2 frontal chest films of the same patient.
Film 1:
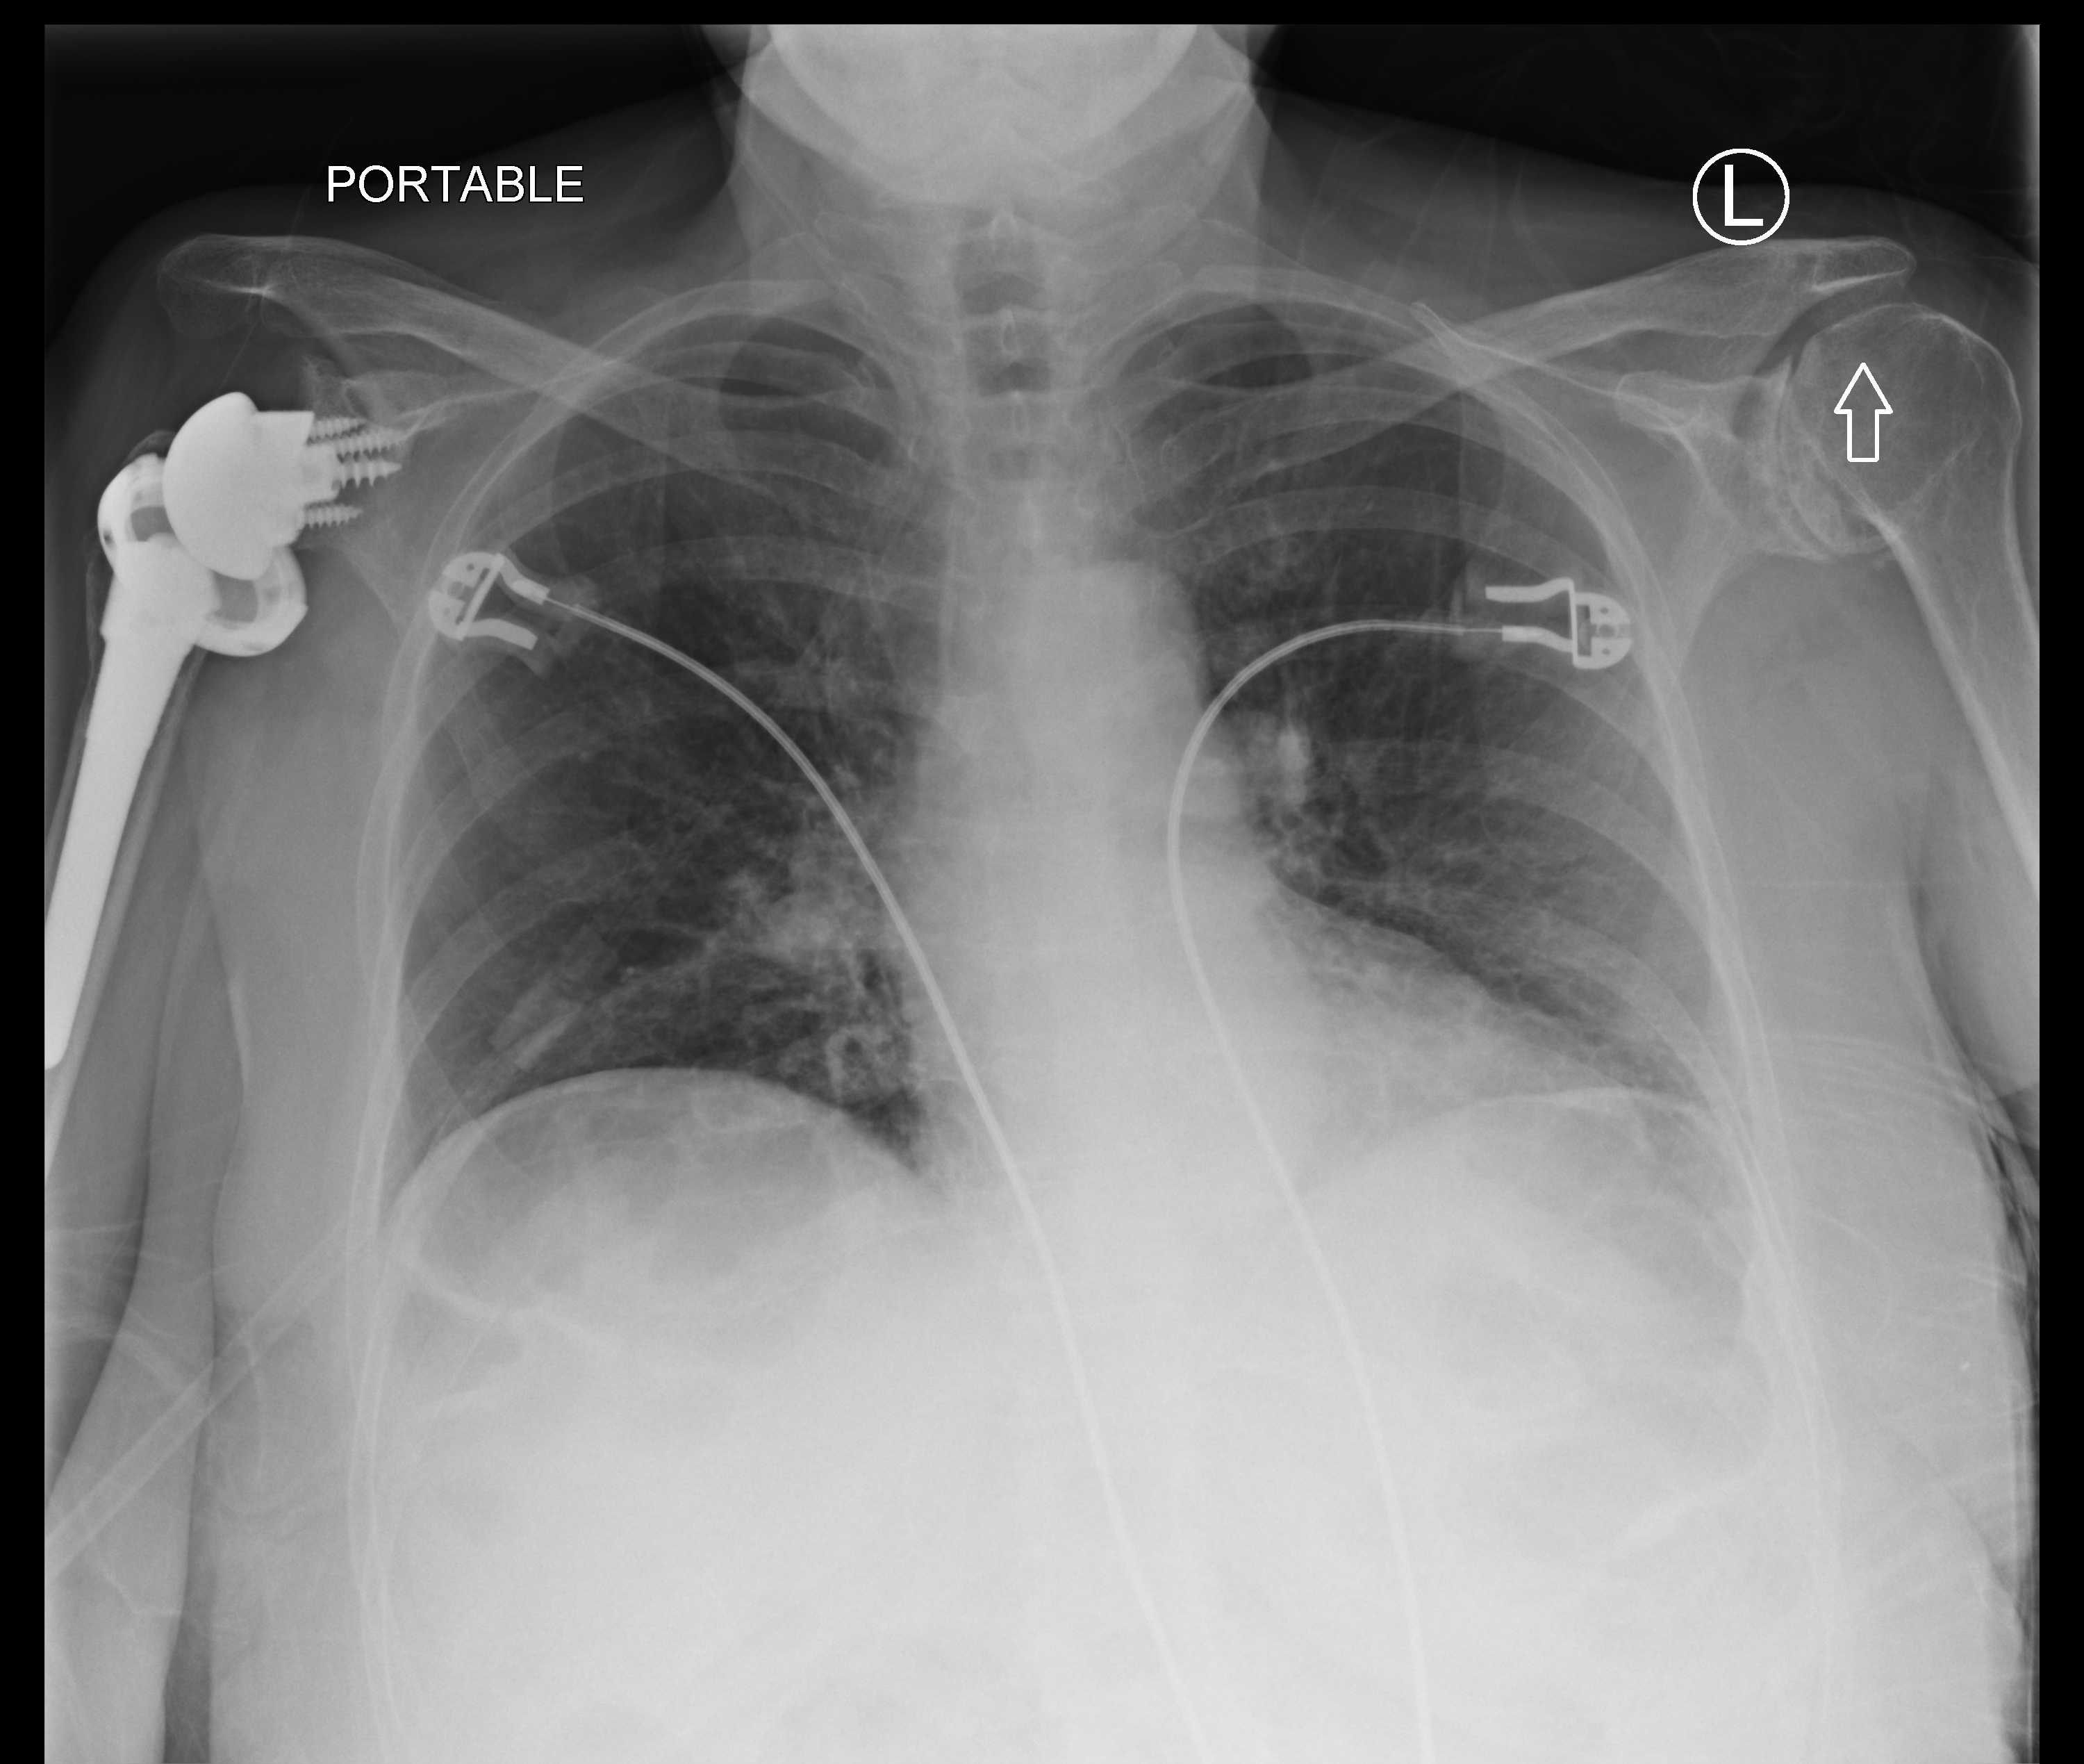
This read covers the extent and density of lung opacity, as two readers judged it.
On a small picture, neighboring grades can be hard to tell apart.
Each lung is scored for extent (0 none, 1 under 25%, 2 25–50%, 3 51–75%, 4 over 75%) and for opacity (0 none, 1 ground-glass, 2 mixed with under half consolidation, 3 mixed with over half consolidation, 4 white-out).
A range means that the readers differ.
Right lung extent 0, opacity 0; left lung extent 1, opacity 1. Mean totals: extent 1 of 8, opacity 1 of 8.
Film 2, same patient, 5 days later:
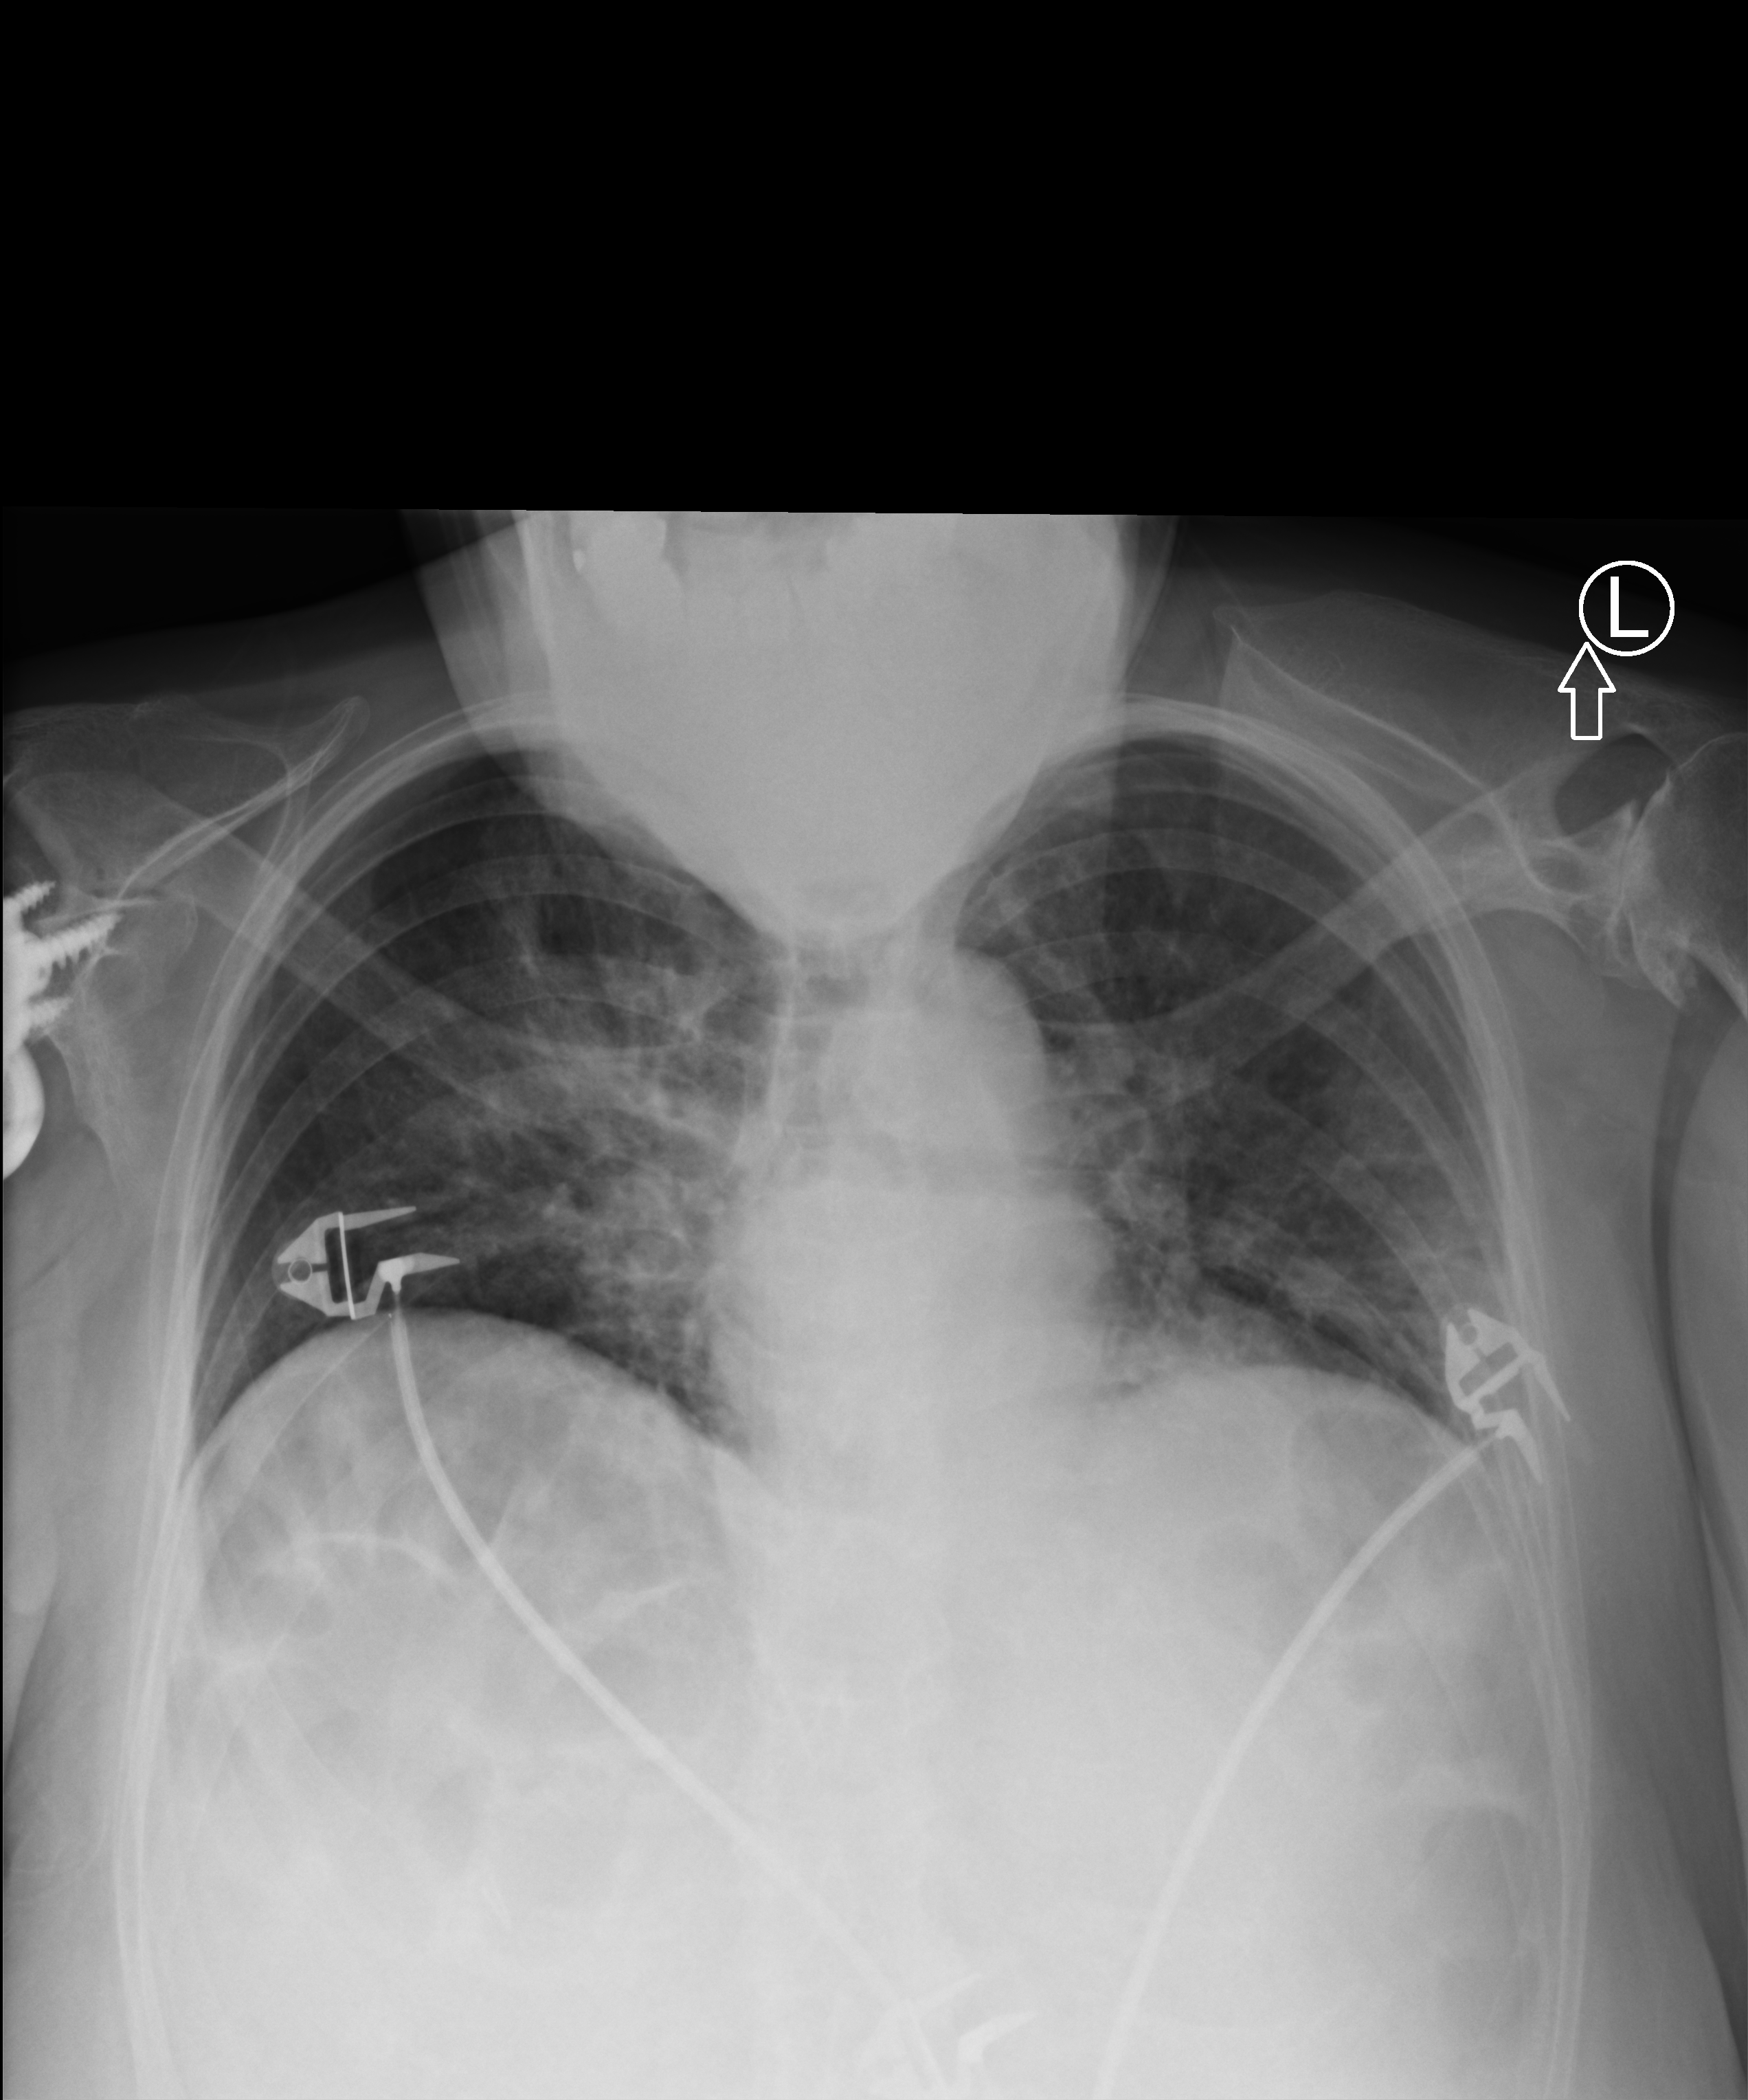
Right lung extent 2, opacity 2; left lung extent 1, opacity 1. Mean totals: extent 3 of 8, opacity 3 of 8.
Note: bibasilar airspace disease.
From the first film to the last, mean total extent rose from 1 to 3 of 8.